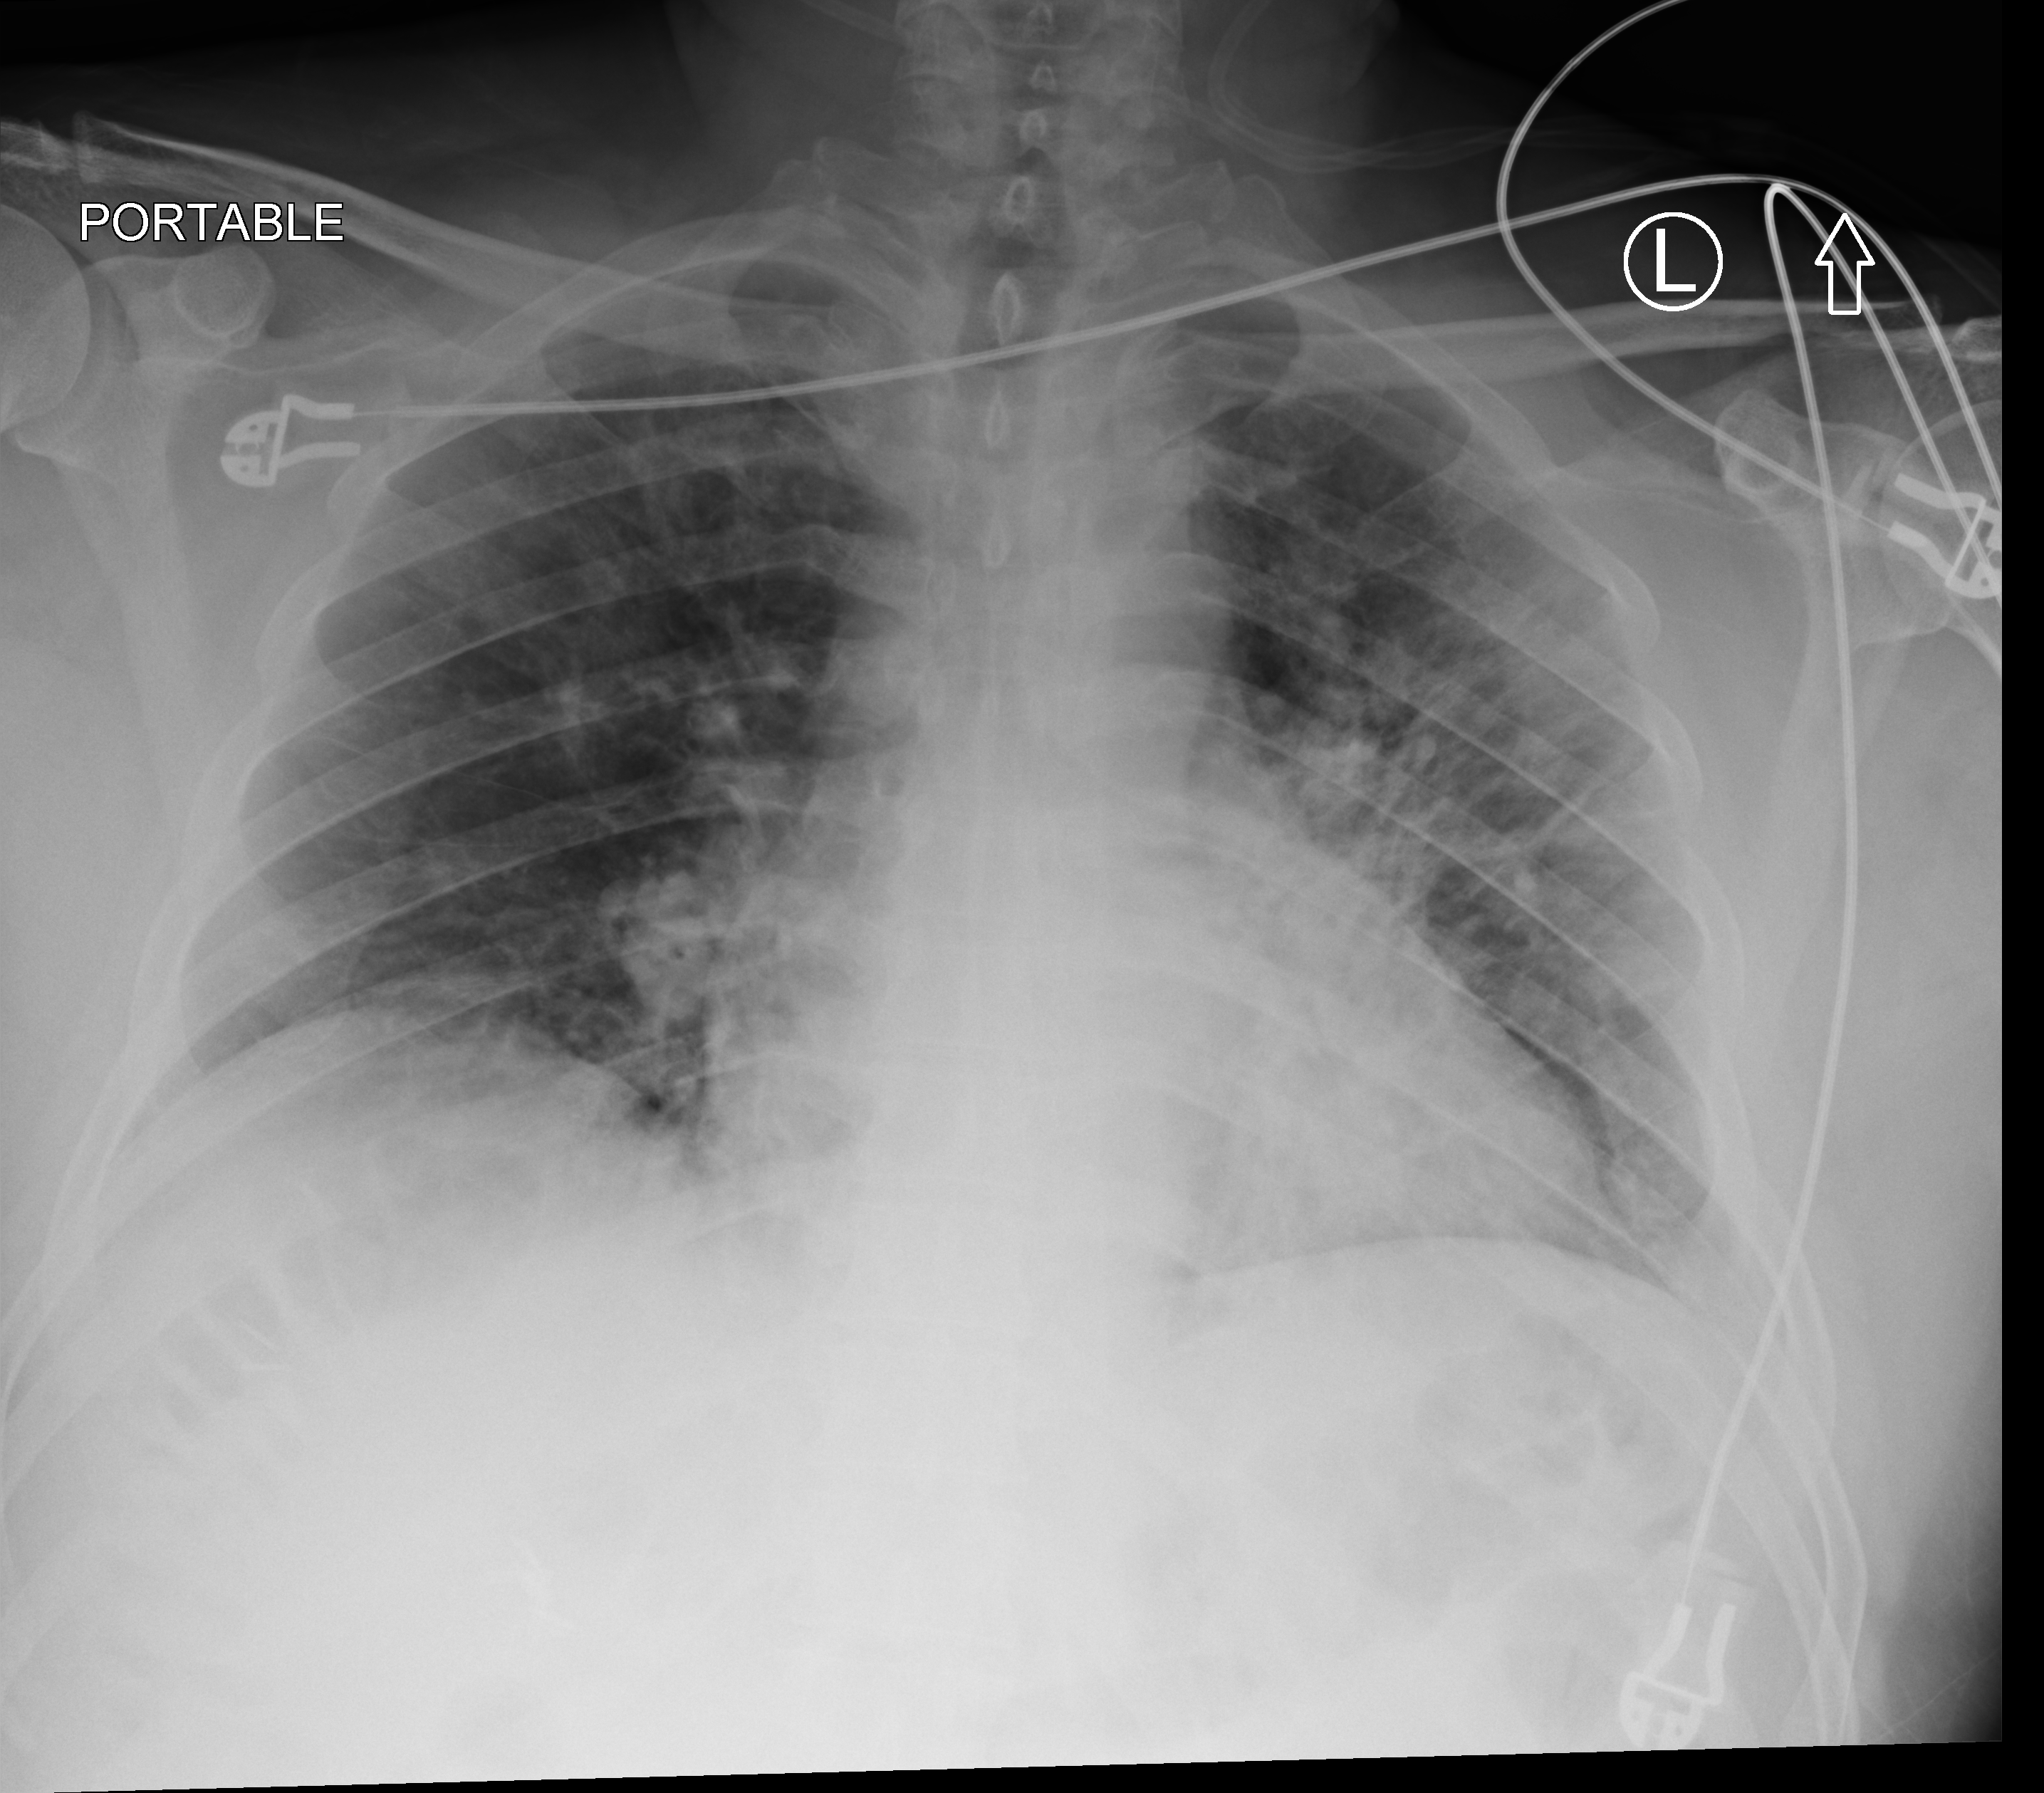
Frontal chest radiograph.
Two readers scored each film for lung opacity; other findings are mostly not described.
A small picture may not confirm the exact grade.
Right lung: one reader saw ground-glass opacity, involving under 25%; the other saw mixed opacity, mostly ground-glass, involving under 25%. Left lung: mixed opacity, mostly ground-glass, involving 51–75%.